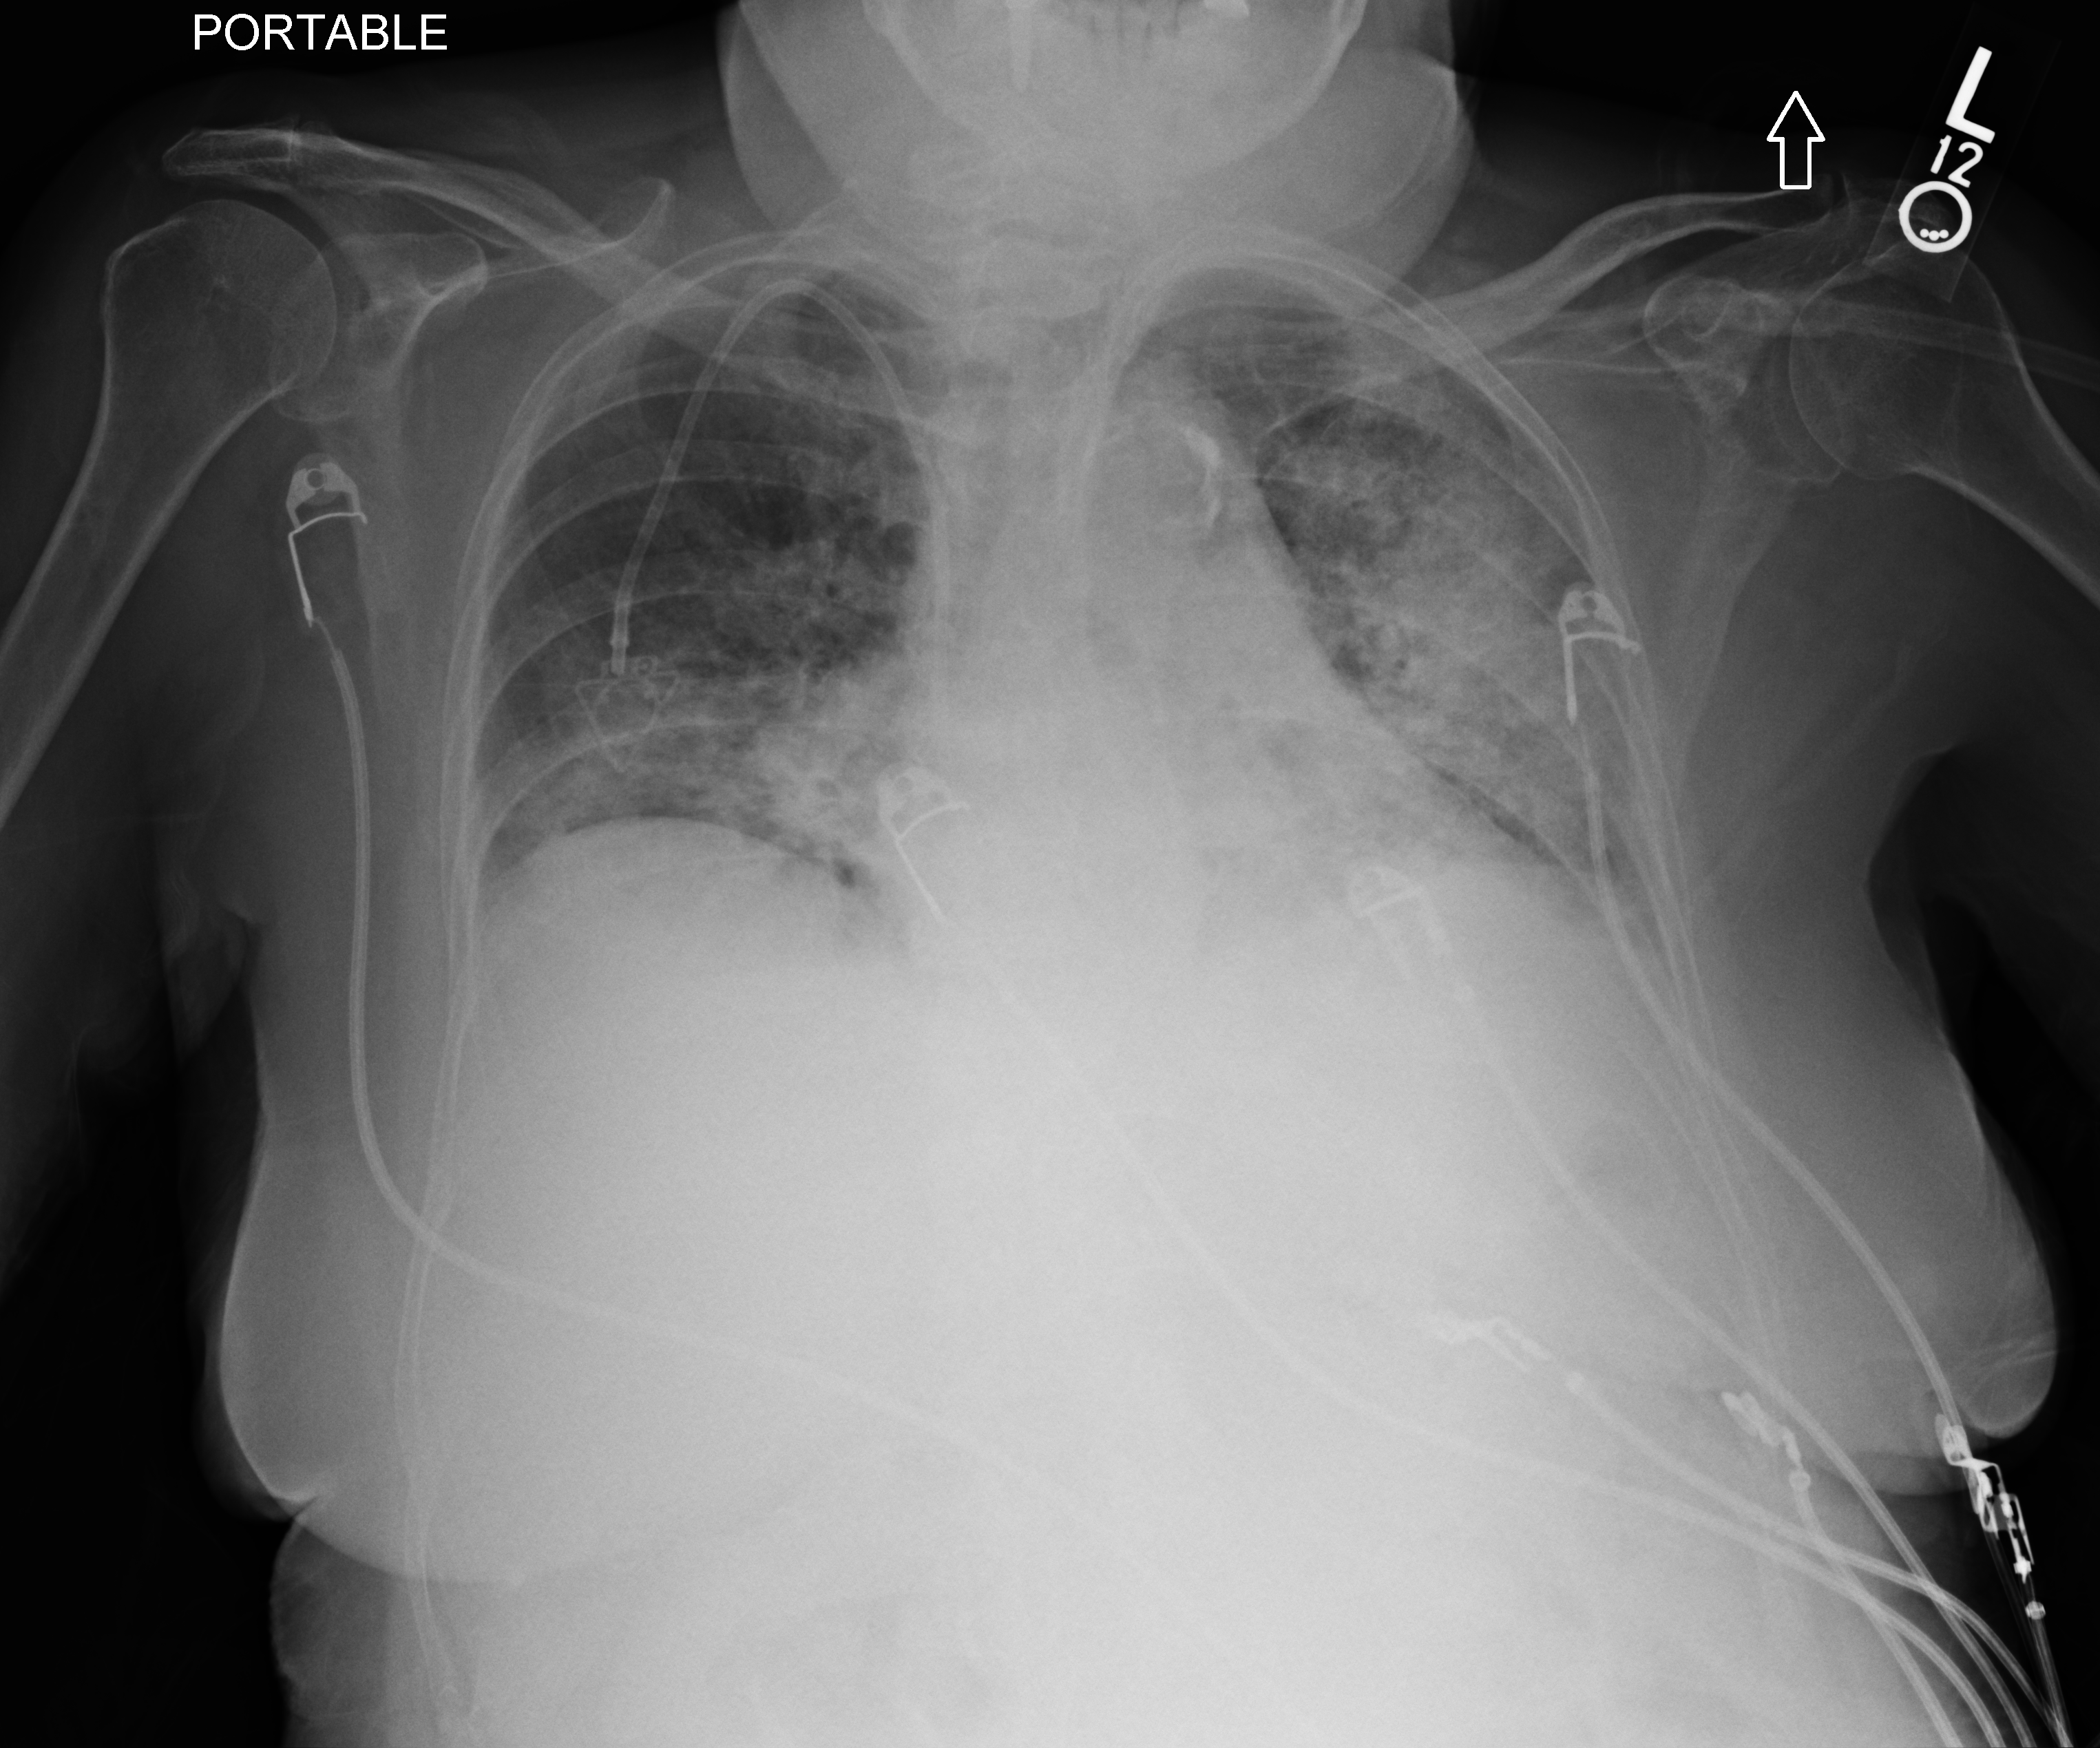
Frontal chest radiograph.
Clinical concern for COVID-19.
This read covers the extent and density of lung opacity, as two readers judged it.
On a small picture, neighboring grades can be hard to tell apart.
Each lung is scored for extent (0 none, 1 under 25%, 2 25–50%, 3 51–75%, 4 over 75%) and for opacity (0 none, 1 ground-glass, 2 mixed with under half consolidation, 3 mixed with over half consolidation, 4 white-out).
Reader 1: extent right 2, left 4 (total 6); opacity right 3, left 4 (total 7).
Reader 2: extent right 2, left 4 (total 6); opacity right 3, left 4 (total 7).